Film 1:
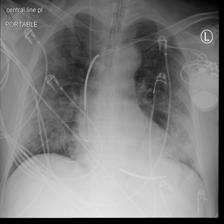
Frontal chest radiograph.
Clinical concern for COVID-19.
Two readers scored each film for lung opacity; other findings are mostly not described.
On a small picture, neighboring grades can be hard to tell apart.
Right lung: mixed opacity, mostly ground-glass, involving 51–75%. Left lung: mixed opacity, mostly ground-glass, involving 25–75% (readers differ).
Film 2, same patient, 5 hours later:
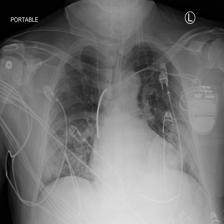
Right lung: mixed opacity, mostly ground-glass, involving 51–75%. Left lung: mixed opacity, mostly ground-glass, involving 25–50%.
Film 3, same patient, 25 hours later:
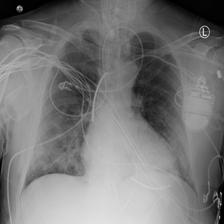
Right lung: one reader saw ground-glass opacity, involving 25–50%; the other saw mixed opacity, mostly ground-glass, involving 51–75%. Left lung: one reader saw mixed opacity, mostly ground-glass, involving under 25%; the other saw ground-glass opacity, involving 25–50%.
From the first film to the last, mean total extent fell from 5.5 to 4 of 8.